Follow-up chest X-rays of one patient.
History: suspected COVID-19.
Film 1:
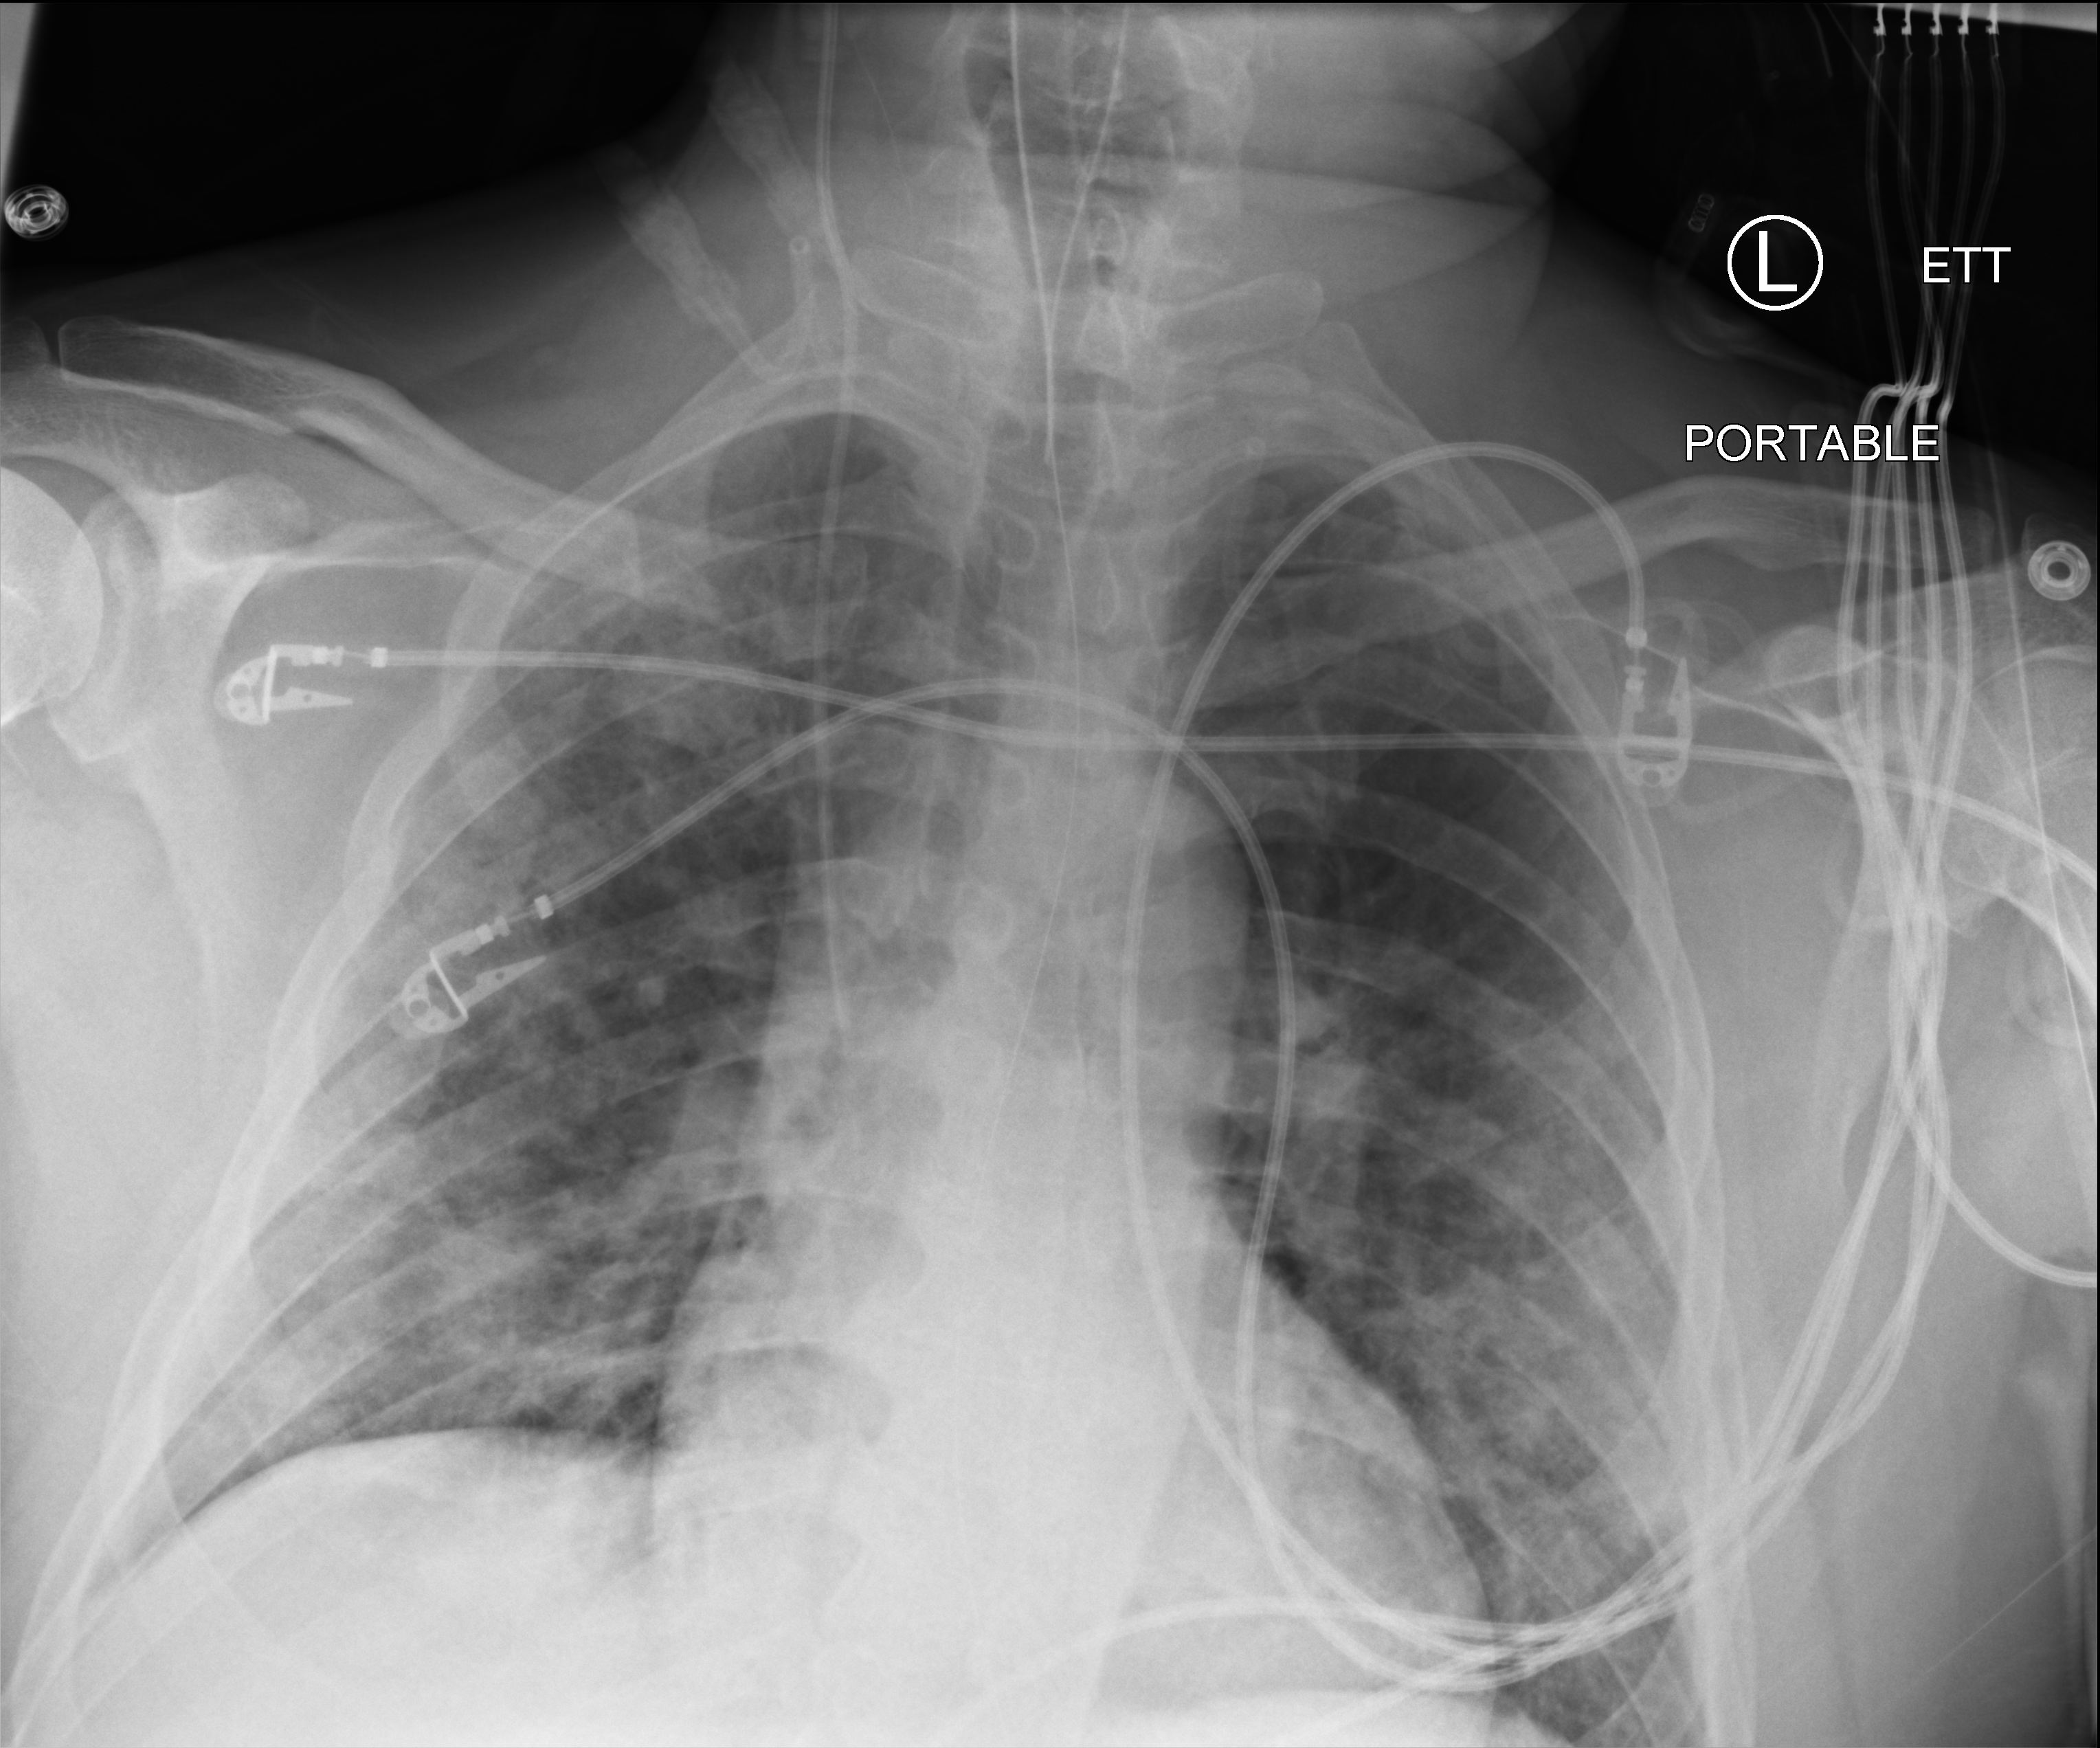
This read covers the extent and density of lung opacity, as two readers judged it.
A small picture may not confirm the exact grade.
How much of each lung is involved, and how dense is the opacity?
Right lung: one reader saw ground-glass opacity, involving 51–75%; the other saw mixed opacity, mostly ground-glass, involving over 75%. Left lung: ground-glass opacity, involving 25–75% (readers differ).
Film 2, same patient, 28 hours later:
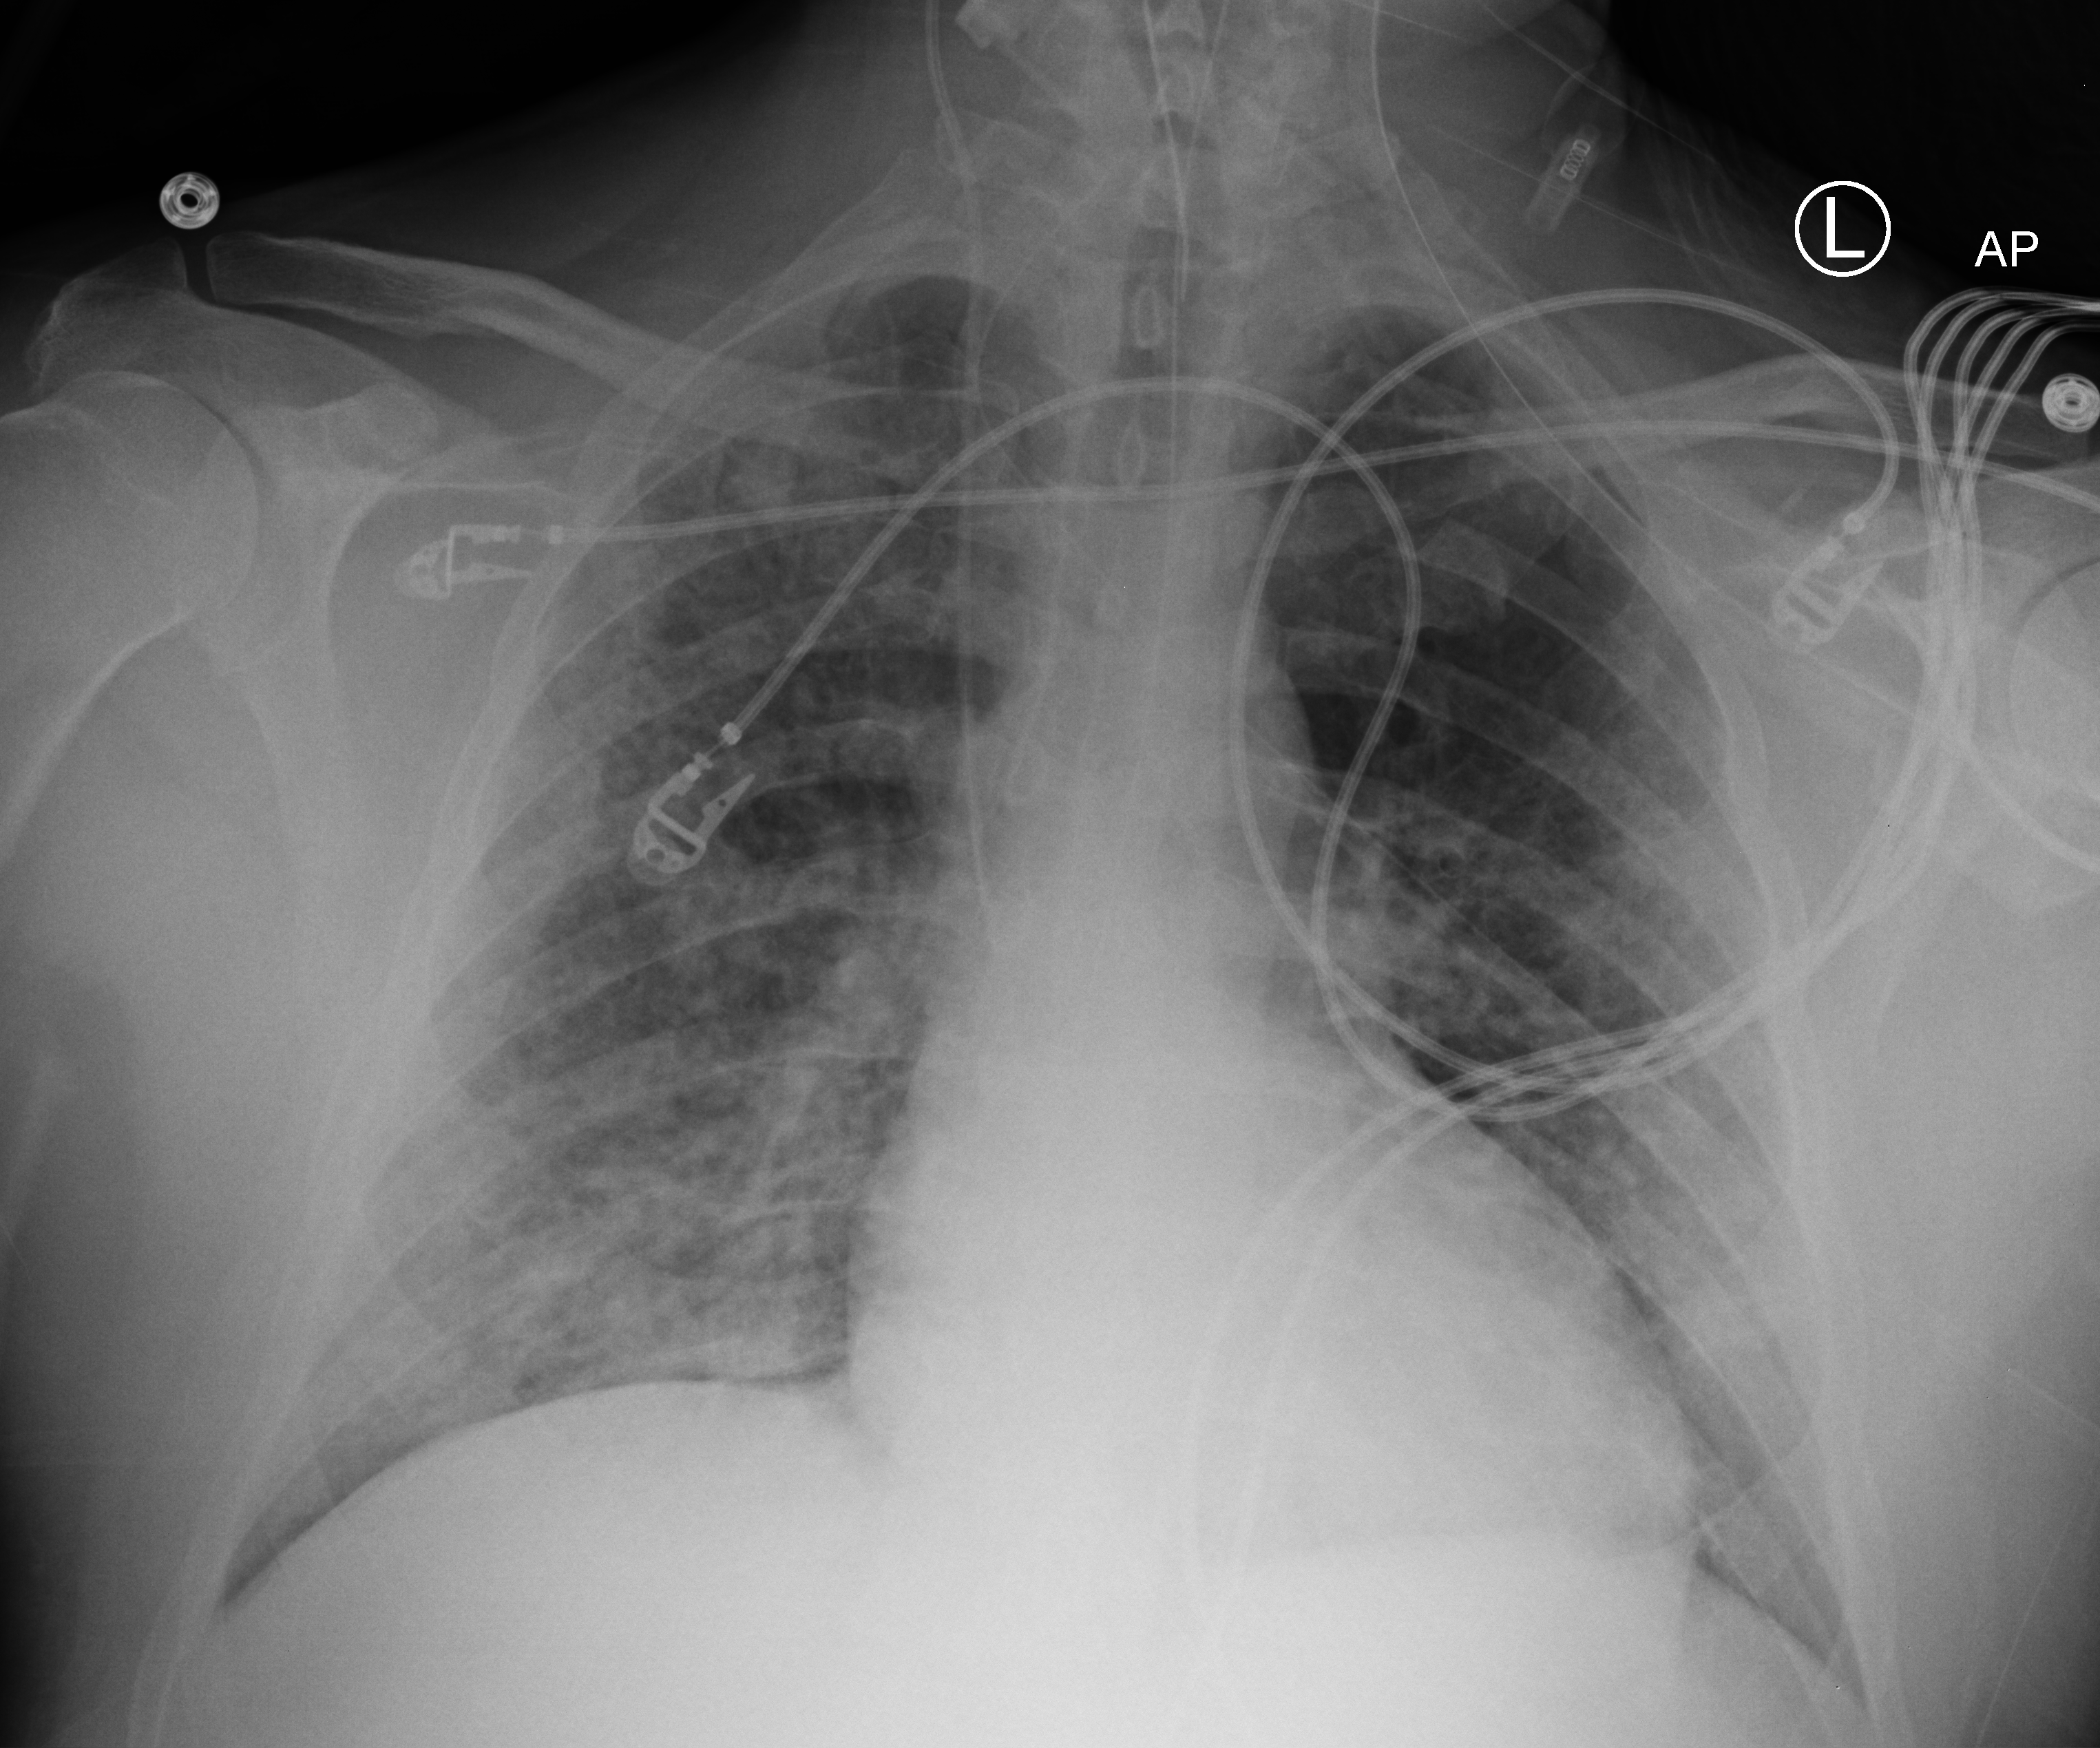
Right lung: one reader saw ground-glass opacity, involving over 75%; the other saw mixed opacity, mostly ground-glass, involving over 75%. Left lung: ground-glass opacity, involving 25–50%.
The first and last films have the same mean total extent, 6 of 8.